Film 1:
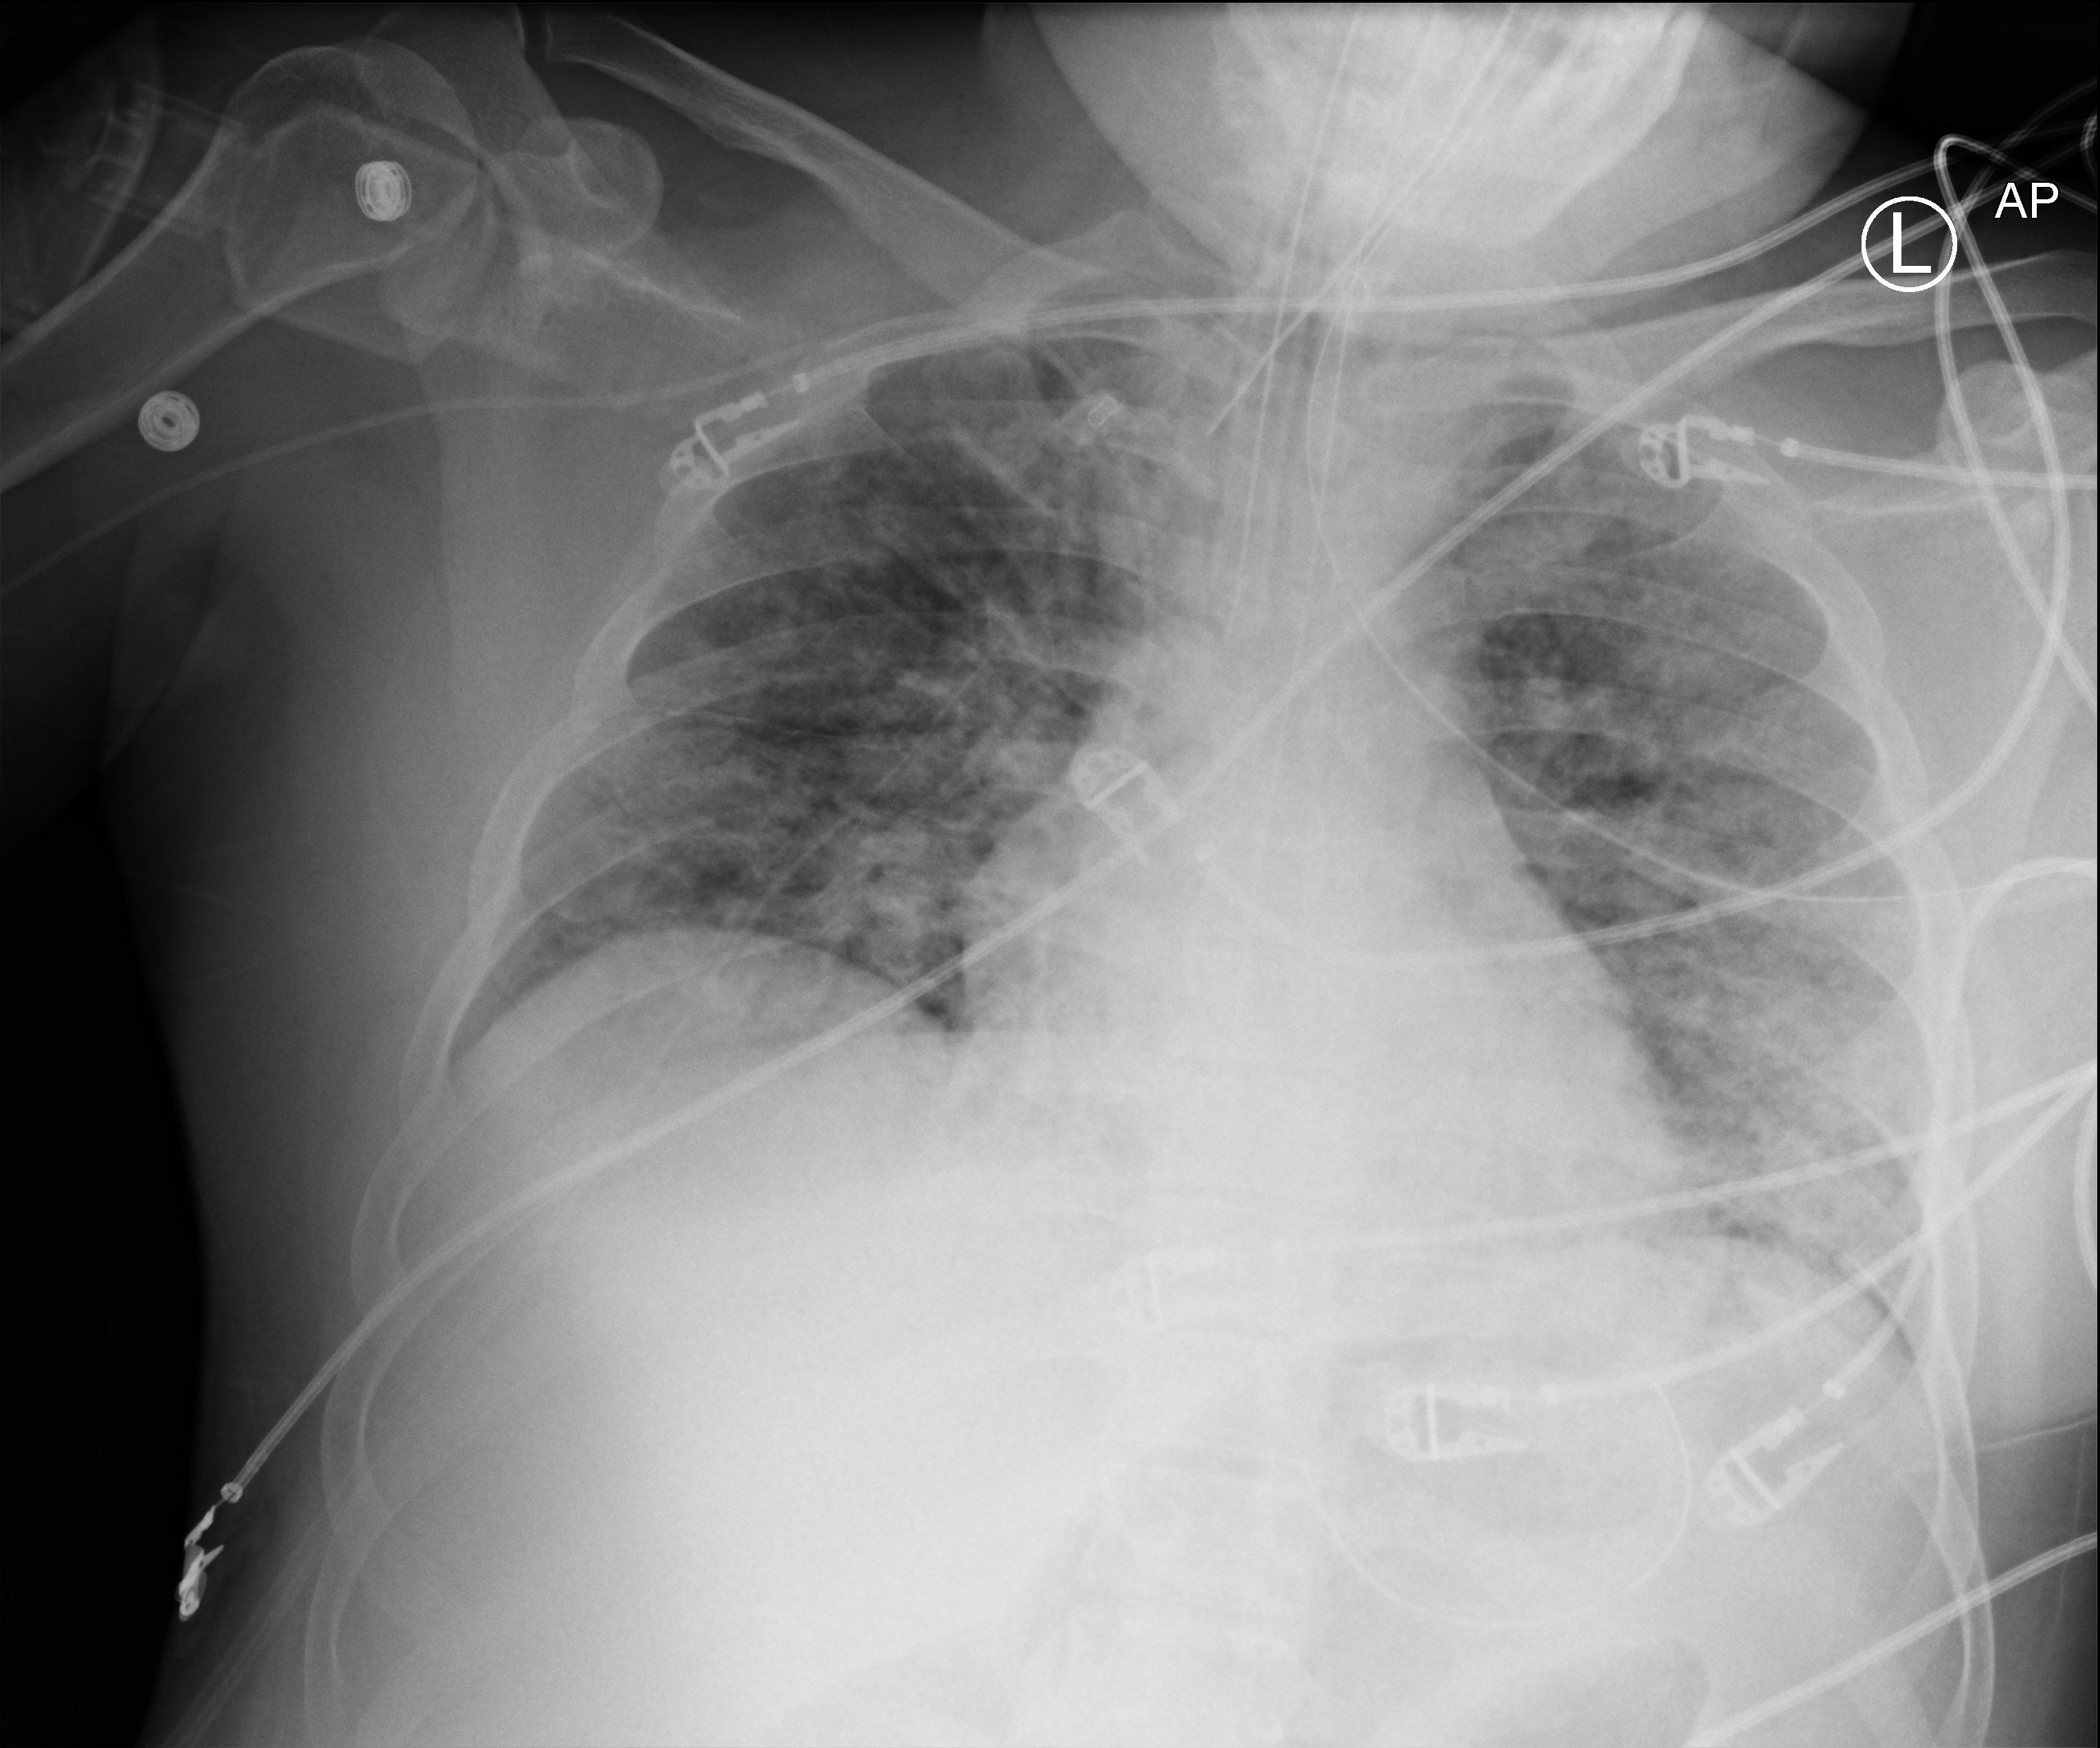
Frontal chest film.
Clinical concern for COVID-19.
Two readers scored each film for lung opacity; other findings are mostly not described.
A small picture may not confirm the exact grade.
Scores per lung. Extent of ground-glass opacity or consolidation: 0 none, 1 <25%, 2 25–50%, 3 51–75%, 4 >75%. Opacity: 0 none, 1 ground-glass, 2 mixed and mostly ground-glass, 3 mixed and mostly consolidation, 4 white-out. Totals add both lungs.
Reader 1: extent right 4, left 4 (total 8); opacity right 2, left 3 (total 5).
Reader 2: extent right 4, left 4 (total 8); opacity right 2, left 2 (total 4).
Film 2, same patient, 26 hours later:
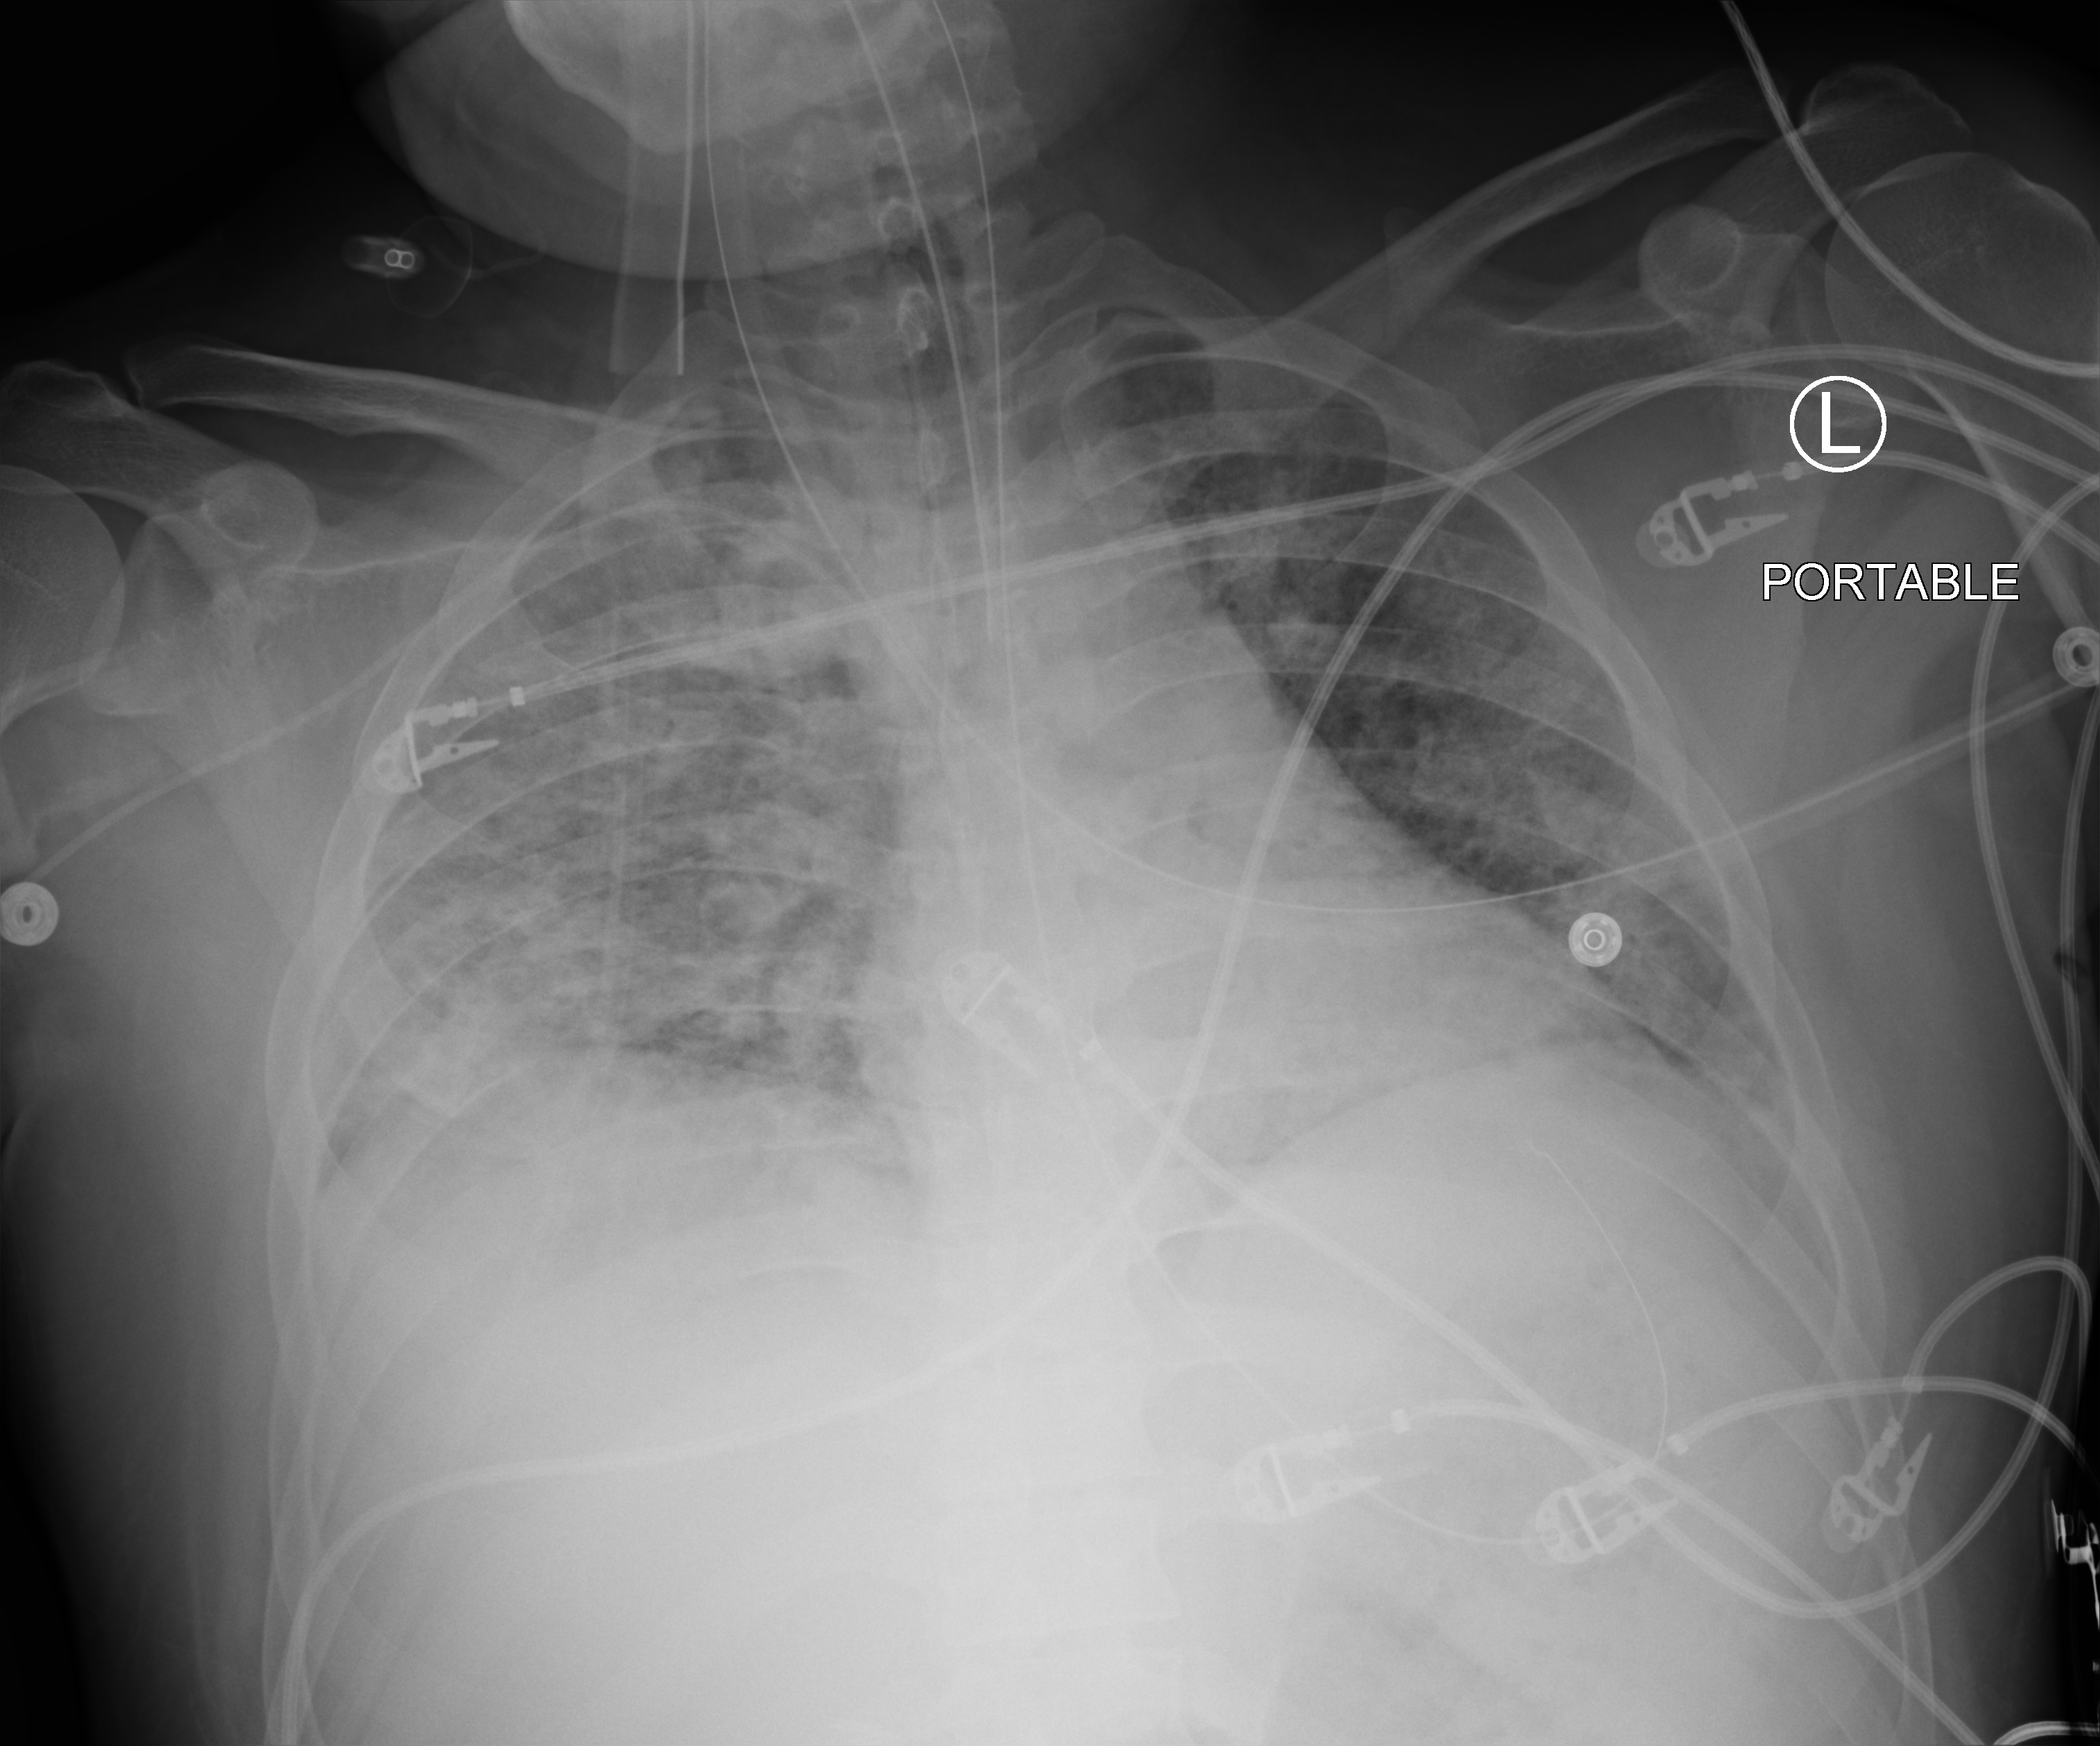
Reader 1: extent right 4, left 4 (total 8); opacity right 3, left 2 (total 5).
Reader 2: extent right 4, left 4 (total 8); opacity right 3, left 2 (total 5).
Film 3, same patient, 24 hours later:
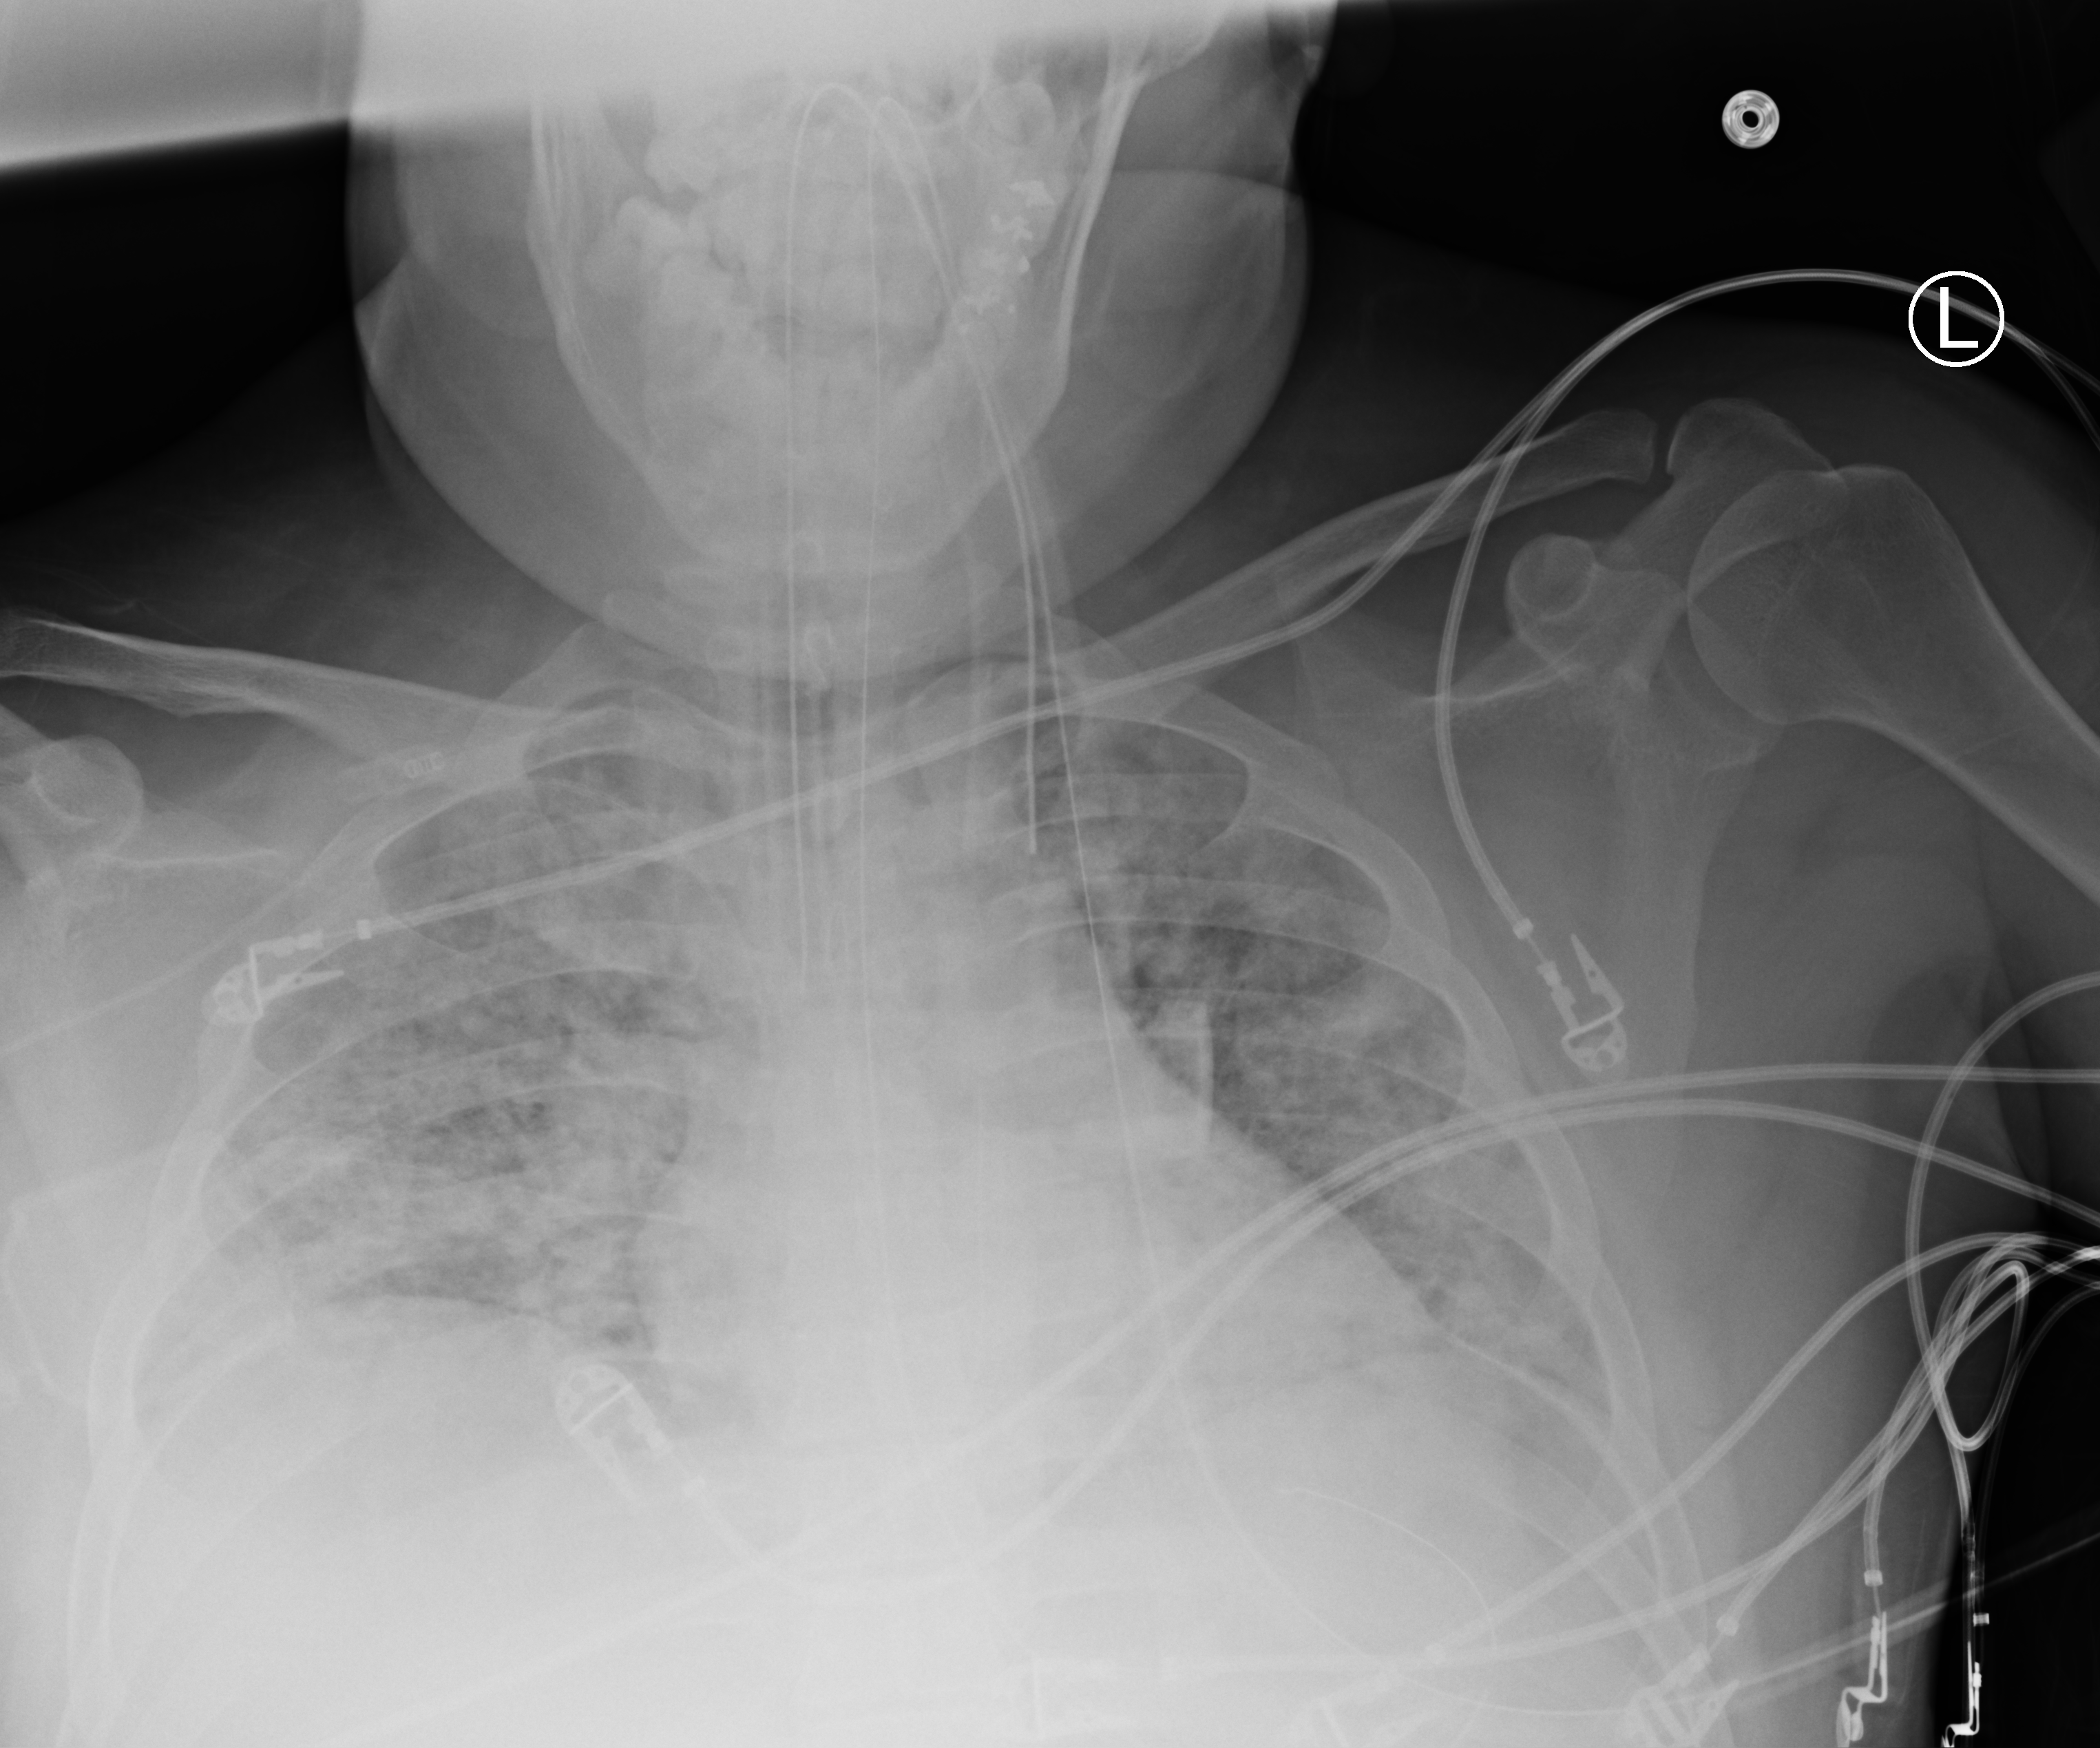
Reader 1: extent right 4, left 4 (total 8); opacity right 4, left 3 (total 7).
Reader 2: extent right 4, left 4 (total 8); opacity right 3, left 3 (total 6).
Mean total extent is 8 of 8 on both the first and the last film.